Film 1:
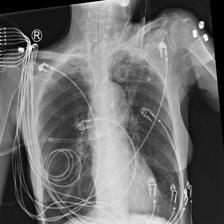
Frontal chest film.
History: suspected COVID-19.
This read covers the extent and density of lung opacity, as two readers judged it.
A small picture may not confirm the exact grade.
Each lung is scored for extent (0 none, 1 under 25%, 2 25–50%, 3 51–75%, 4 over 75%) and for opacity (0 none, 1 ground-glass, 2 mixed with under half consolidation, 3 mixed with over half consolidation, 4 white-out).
Reader 1: extent right 0, left 0 (total 0); opacity right 0, left 0 (total 0).
Reader 2: extent right 0, left 0 (total 0); opacity right 0, left 0 (total 0).
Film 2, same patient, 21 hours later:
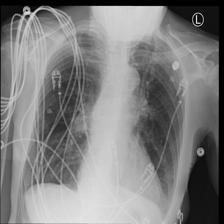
Reader 1: extent right 0, left 0 (total 0); opacity right 0, left 0 (total 0).
Reader 2: extent right 1, left 1 (total 2); opacity right 1, left 1 (total 2).
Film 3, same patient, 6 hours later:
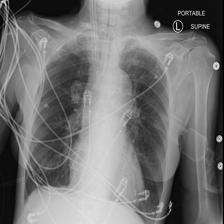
Reader 1: extent right 0, left 0 (total 0); opacity right 0, left 0 (total 0).
Reader 2: extent right 0, left 0 (total 0); opacity right 0, left 0 (total 0).
The first and last films have the same mean total extent, 0 of 8.